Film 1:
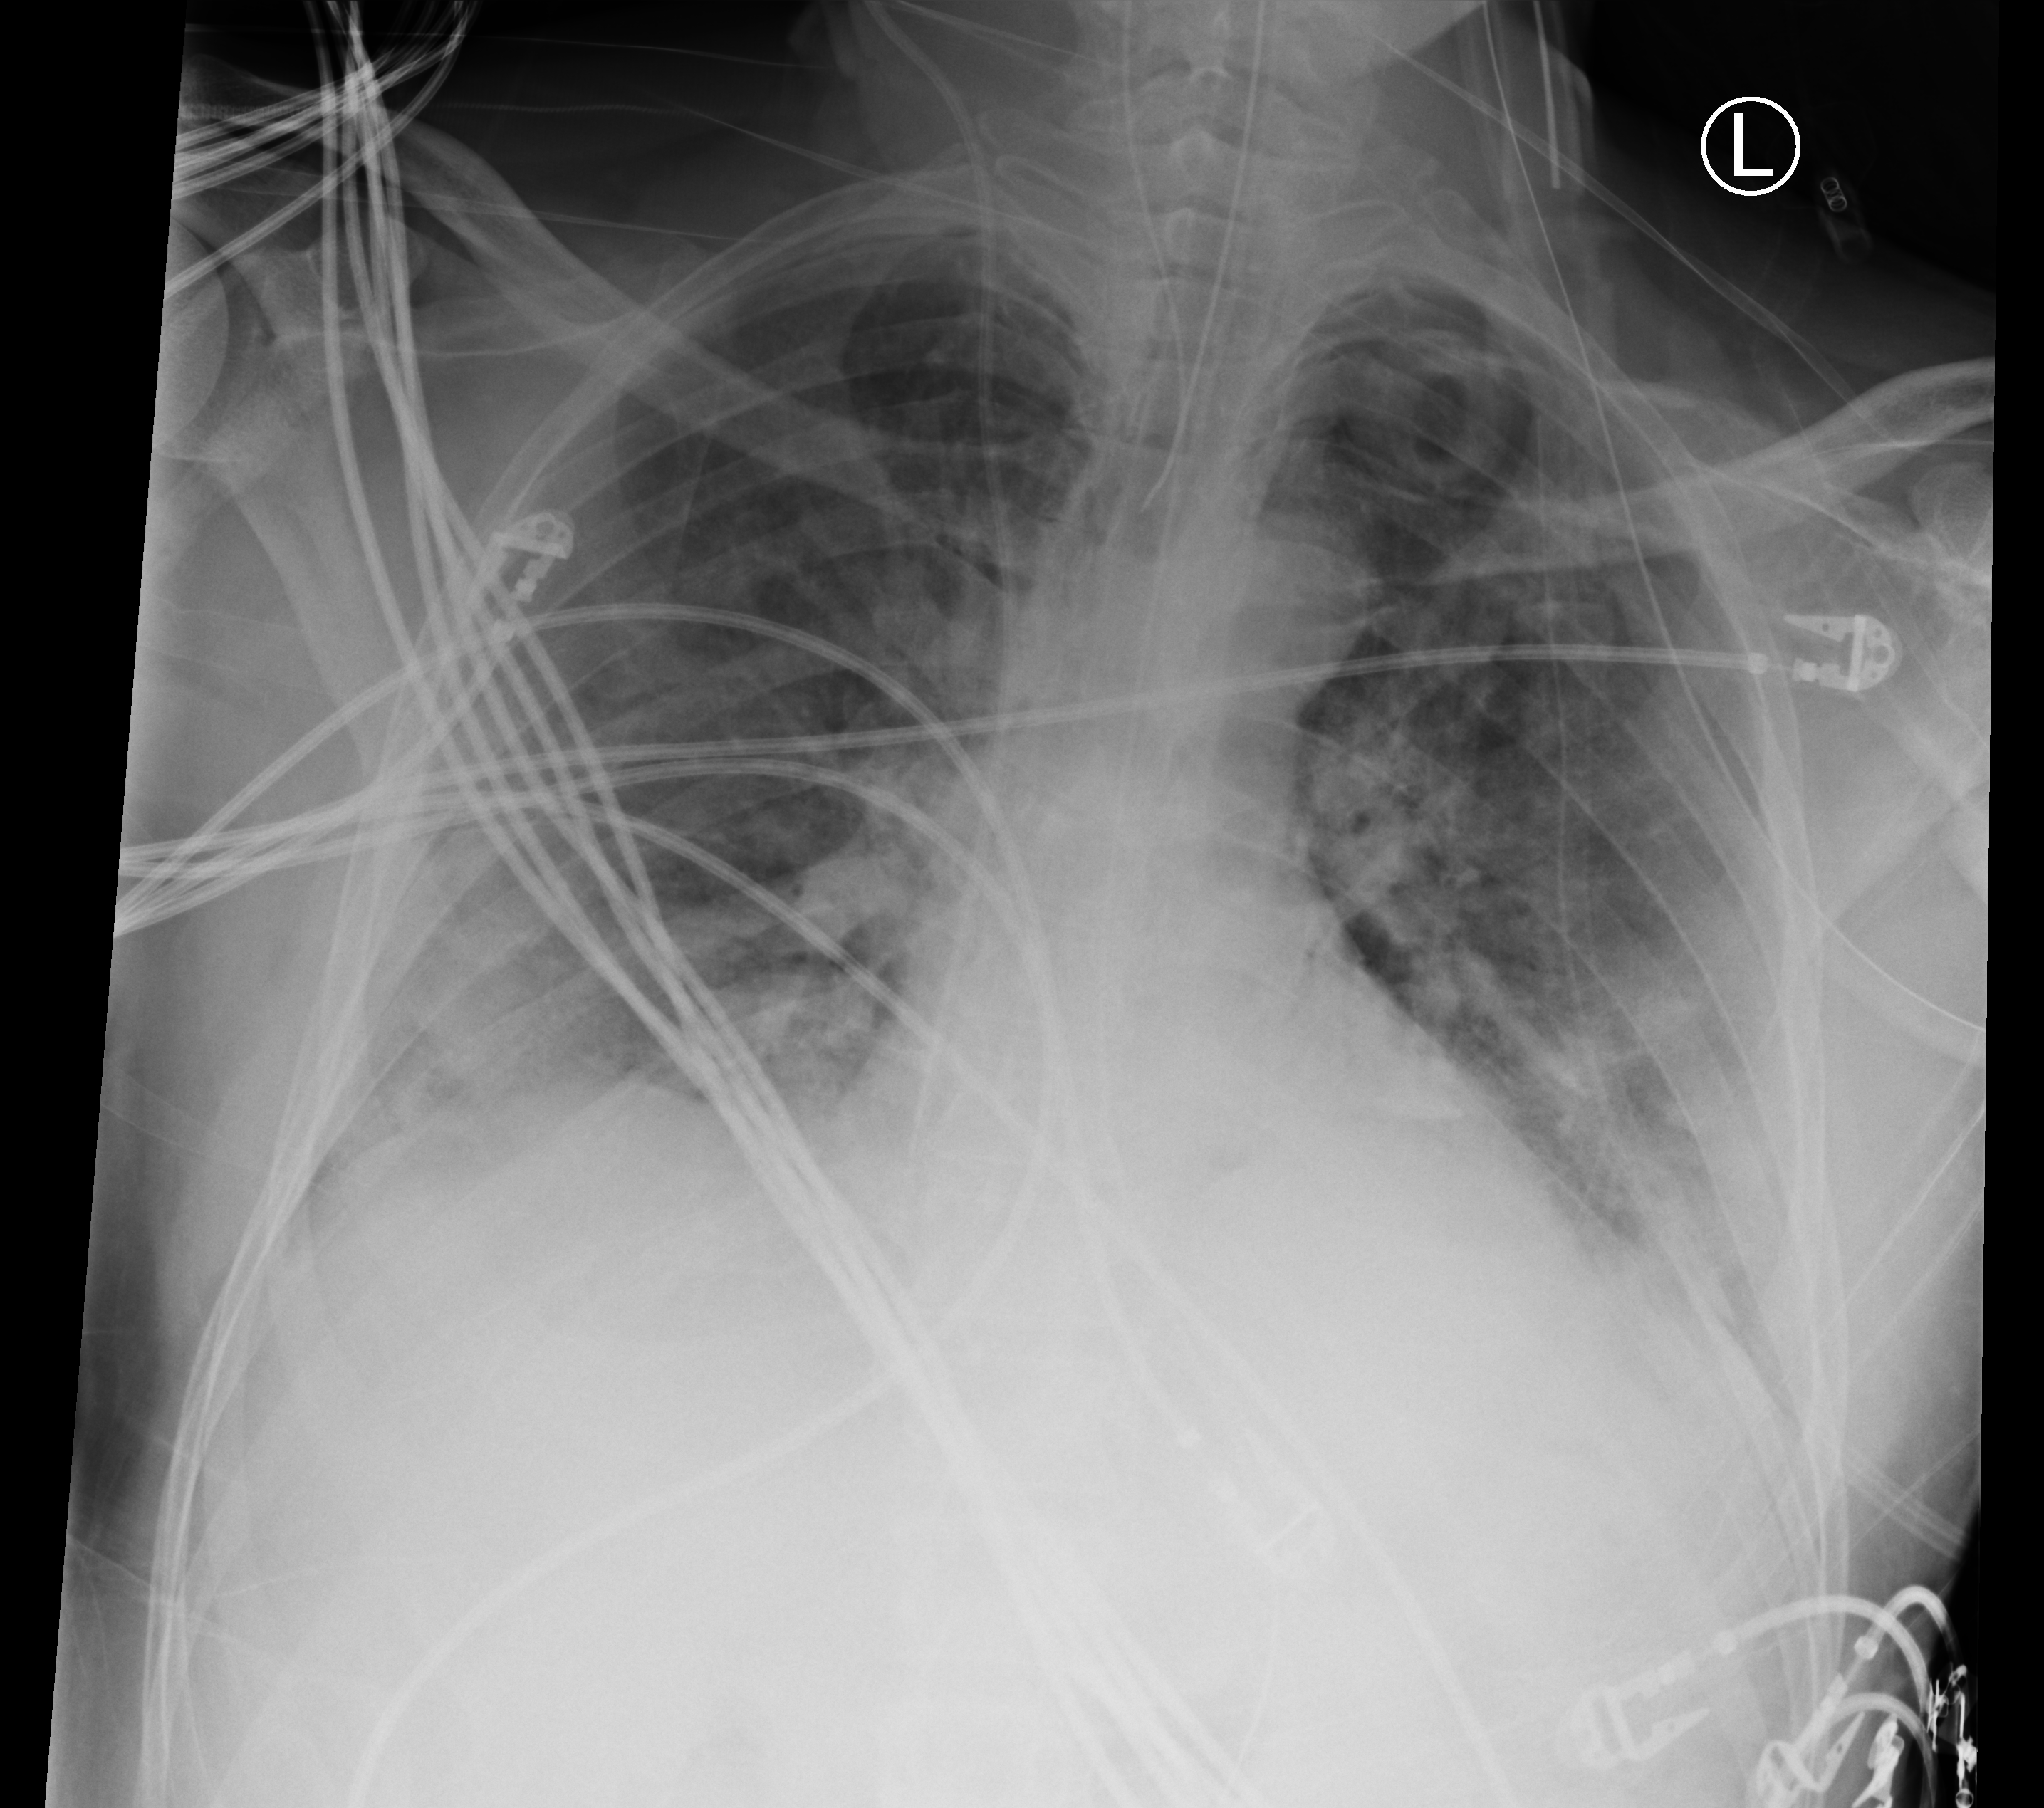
Chest X-ray, frontal view.
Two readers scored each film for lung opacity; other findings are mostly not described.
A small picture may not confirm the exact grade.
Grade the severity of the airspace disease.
Right lung: one reader saw ground-glass opacity, involving 51–75%; the other saw mixed opacity, mostly ground-glass, involving 25–50%. Left lung: one reader saw ground-glass opacity, involving 25–50%; the other saw mixed opacity, mostly ground-glass, involving 25–50%.
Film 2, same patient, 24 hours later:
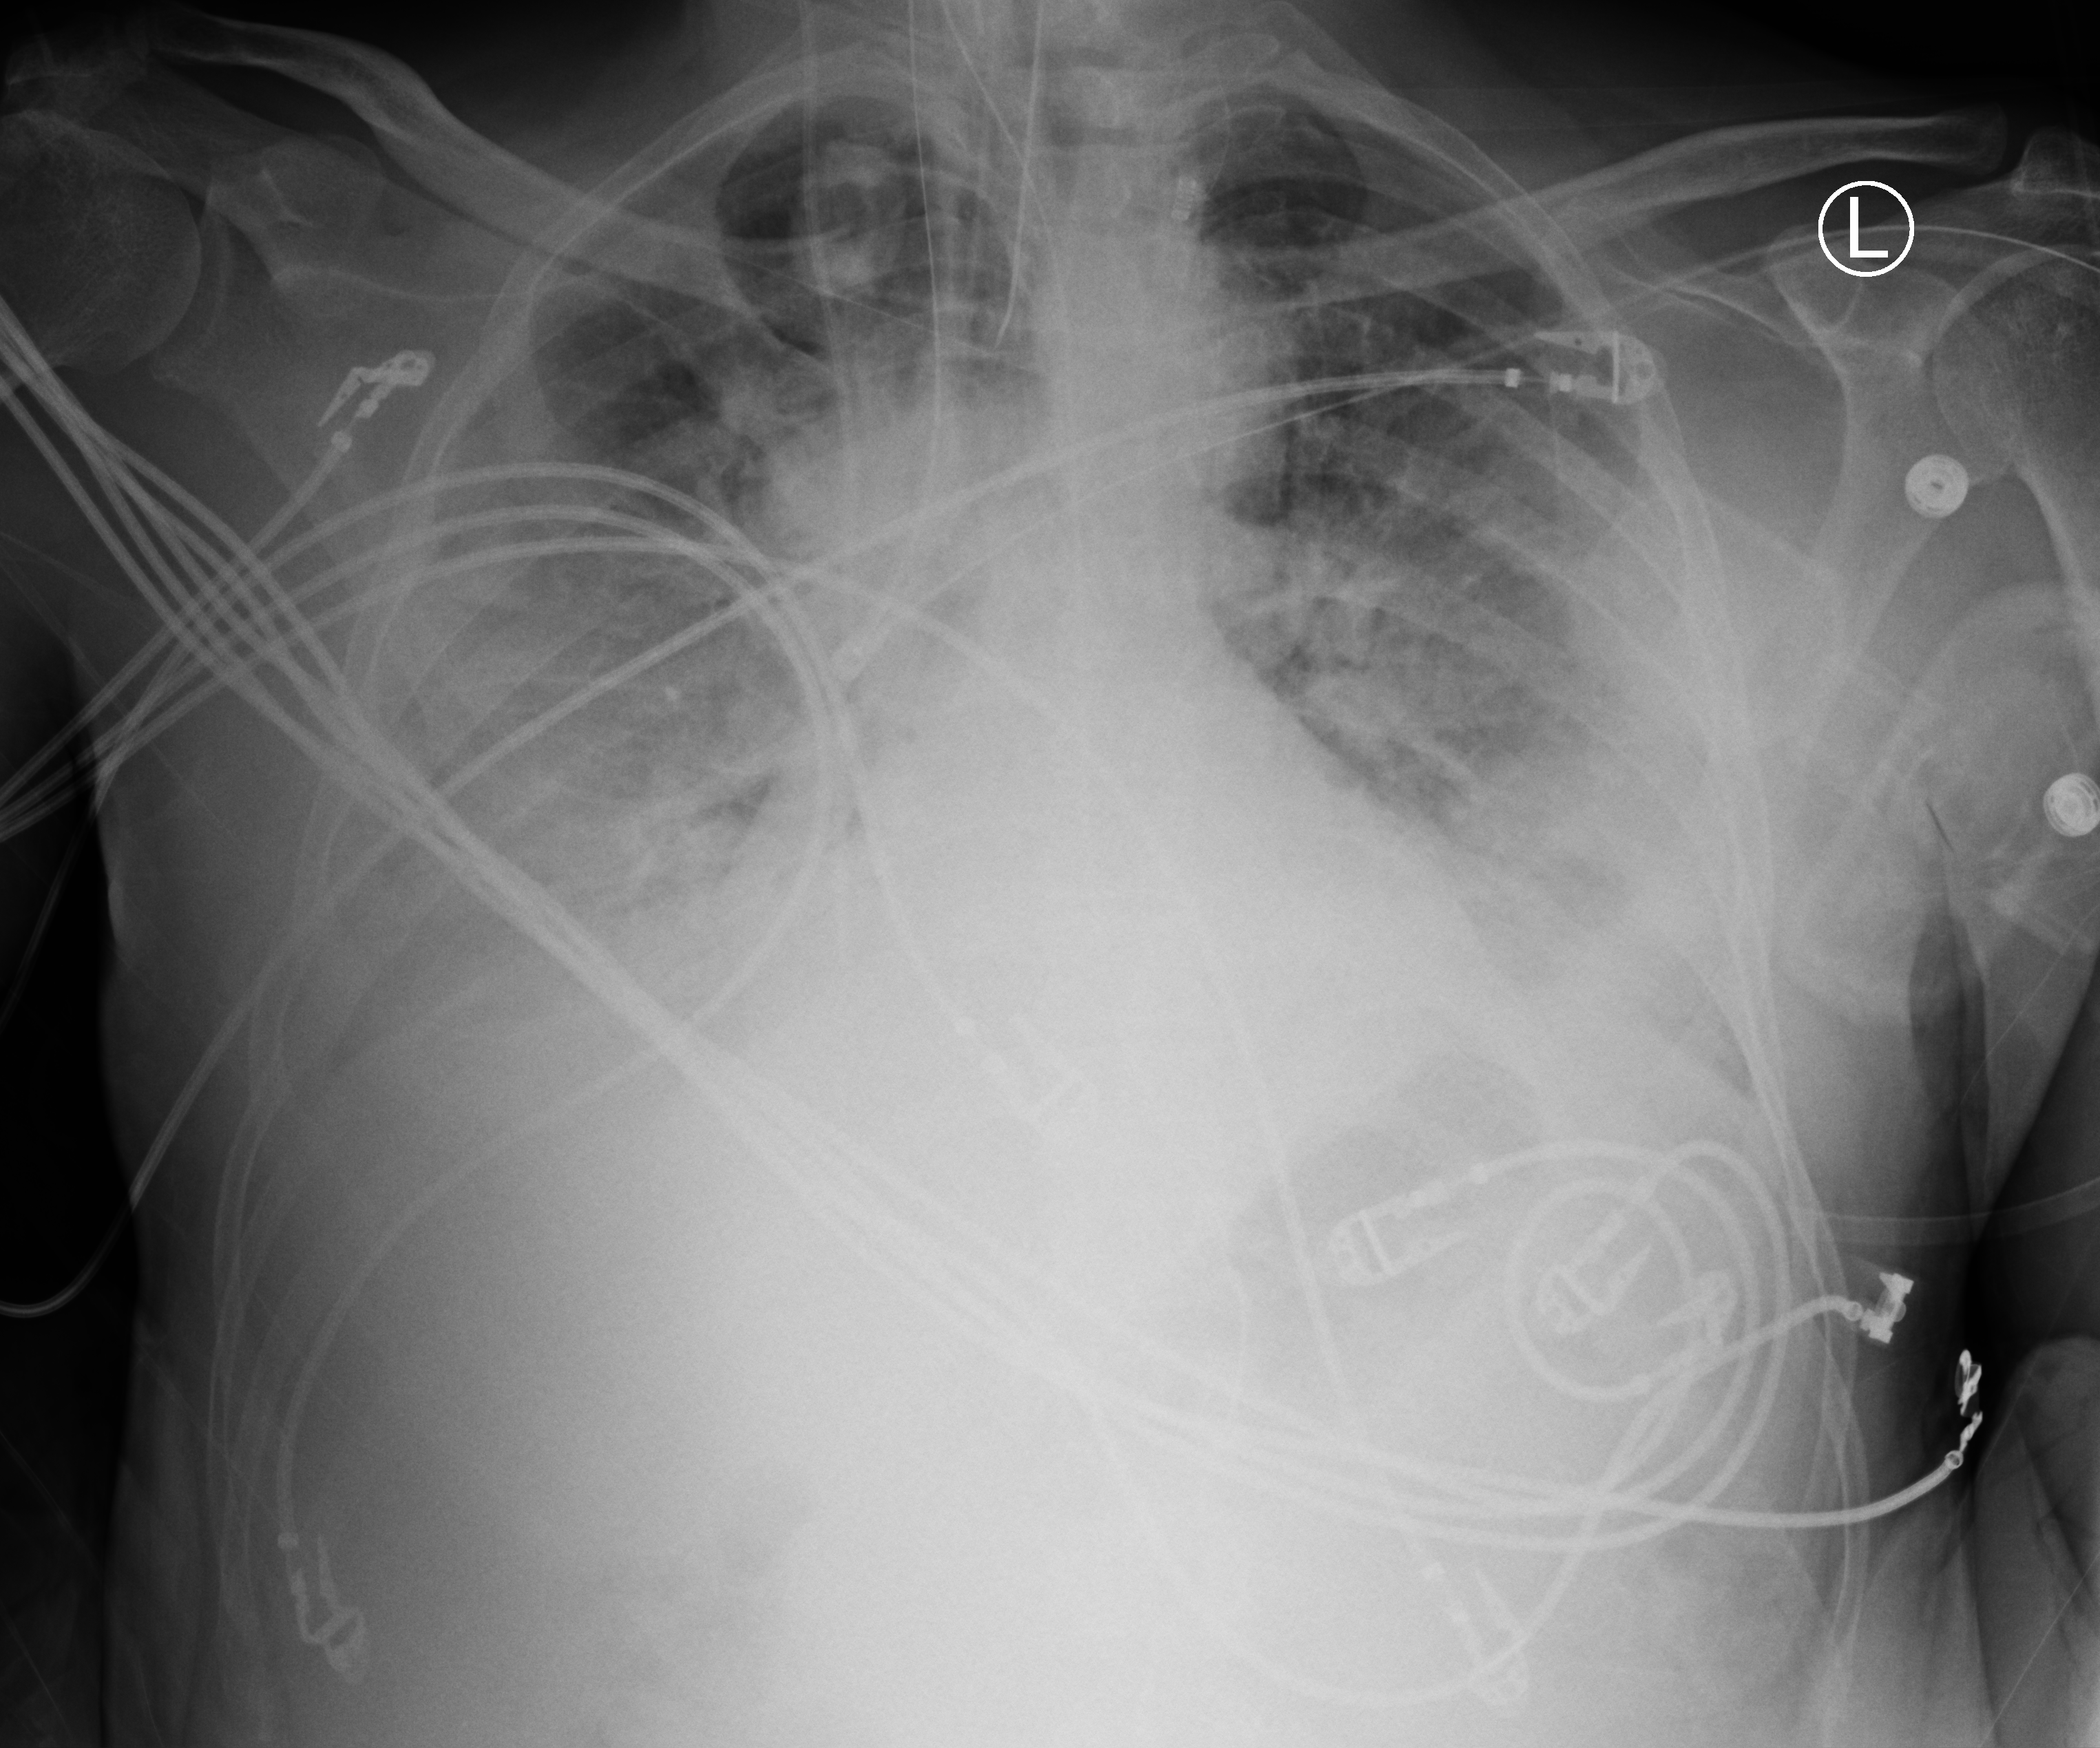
Right lung: mixed opacity, mostly ground-glass, involving 51–75%. Left lung: mixed opacity, mostly ground-glass, involving 51–100% (readers differ).
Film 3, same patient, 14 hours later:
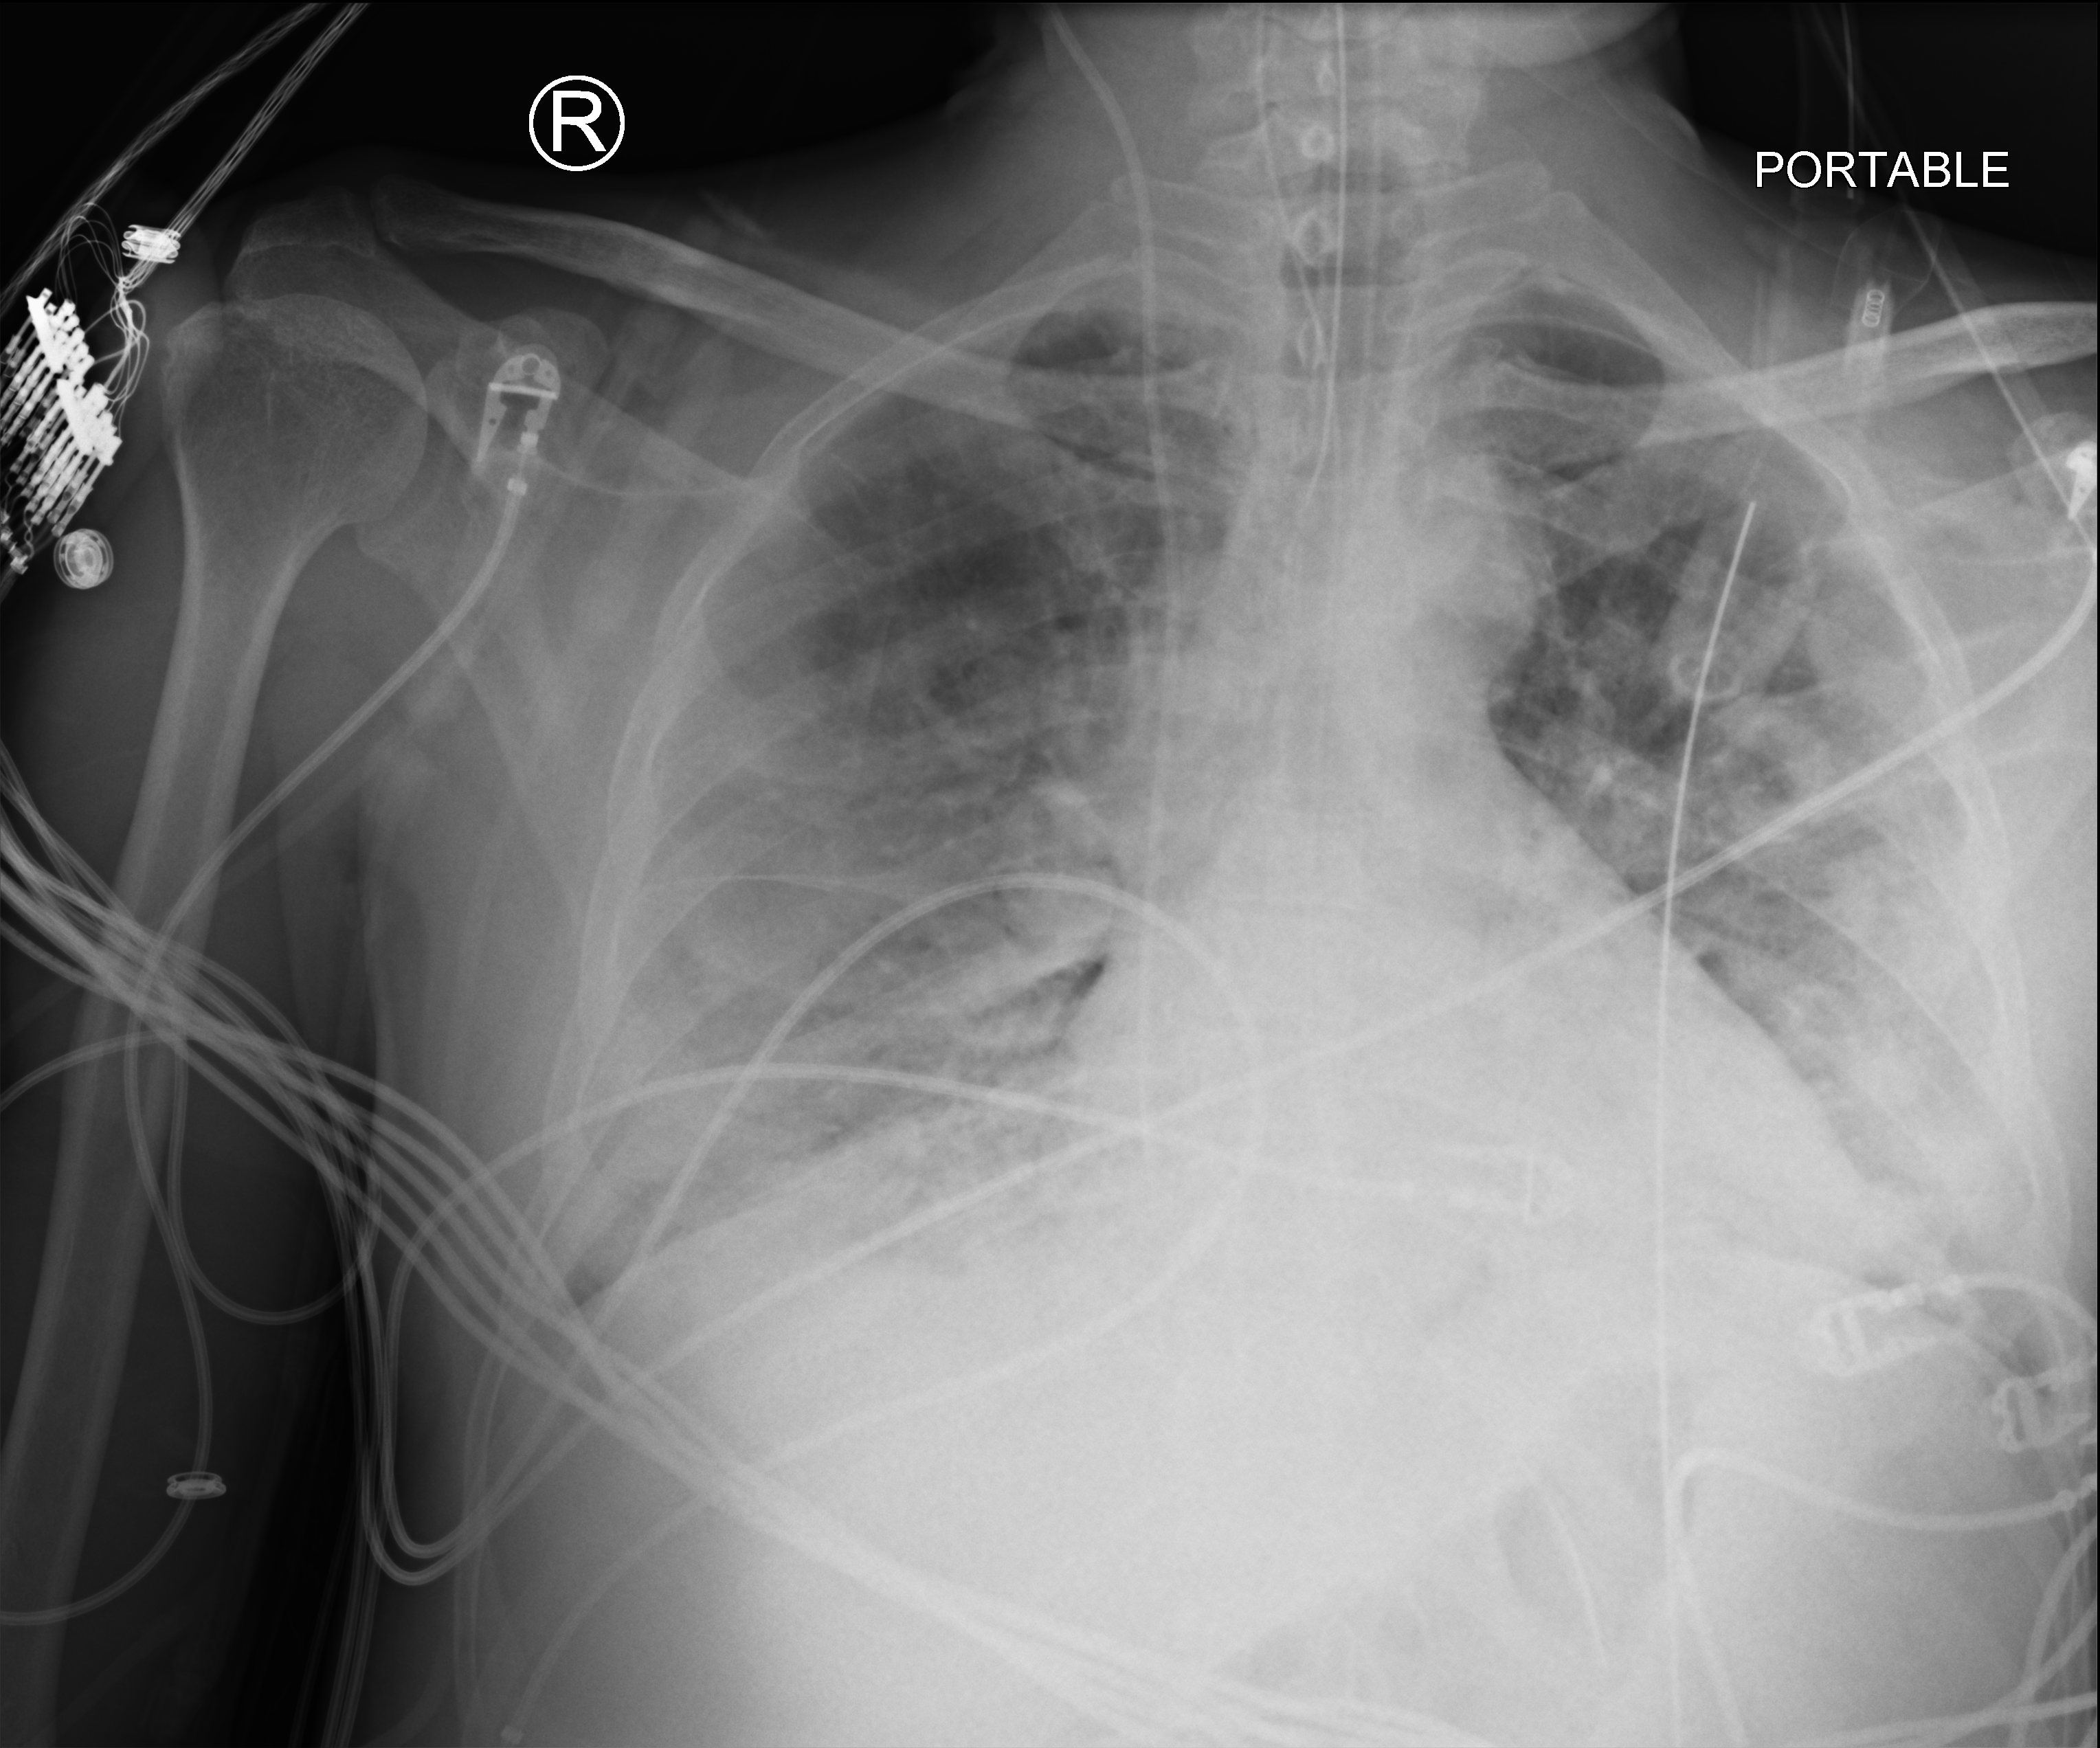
Right lung: one reader saw ground-glass opacity, involving 51–75%; the other saw mixed opacity, mostly ground-glass, involving 51–75%. Left lung: mixed opacity, mostly ground-glass, involving 51–100% (readers differ).
Mean total extent rose from 4.5 of 8 on the first film to 6.5 on the last.